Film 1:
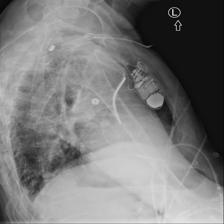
Chest X-ray, frontal view.
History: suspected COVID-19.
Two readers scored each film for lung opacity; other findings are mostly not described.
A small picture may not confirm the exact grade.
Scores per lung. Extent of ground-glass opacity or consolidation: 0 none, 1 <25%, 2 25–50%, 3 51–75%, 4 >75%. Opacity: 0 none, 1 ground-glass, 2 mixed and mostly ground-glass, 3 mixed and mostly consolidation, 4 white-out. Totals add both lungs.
Reader 1: extent right 2, left 1 (total 3); opacity right 1, left 1 (total 2).
Reader 2: extent right 2, left 1 (total 3); opacity right 2, left 2 (total 4).
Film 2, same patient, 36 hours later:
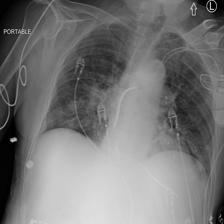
Reader 1: extent right 2, left 2 (total 4); opacity right 1, left 1 (total 2).
Reader 2: extent right 2, left 2 (total 4); opacity right 2, left 2 (total 4).
Mean total extent rose from 3 of 8 on the first film to 4 on the last.